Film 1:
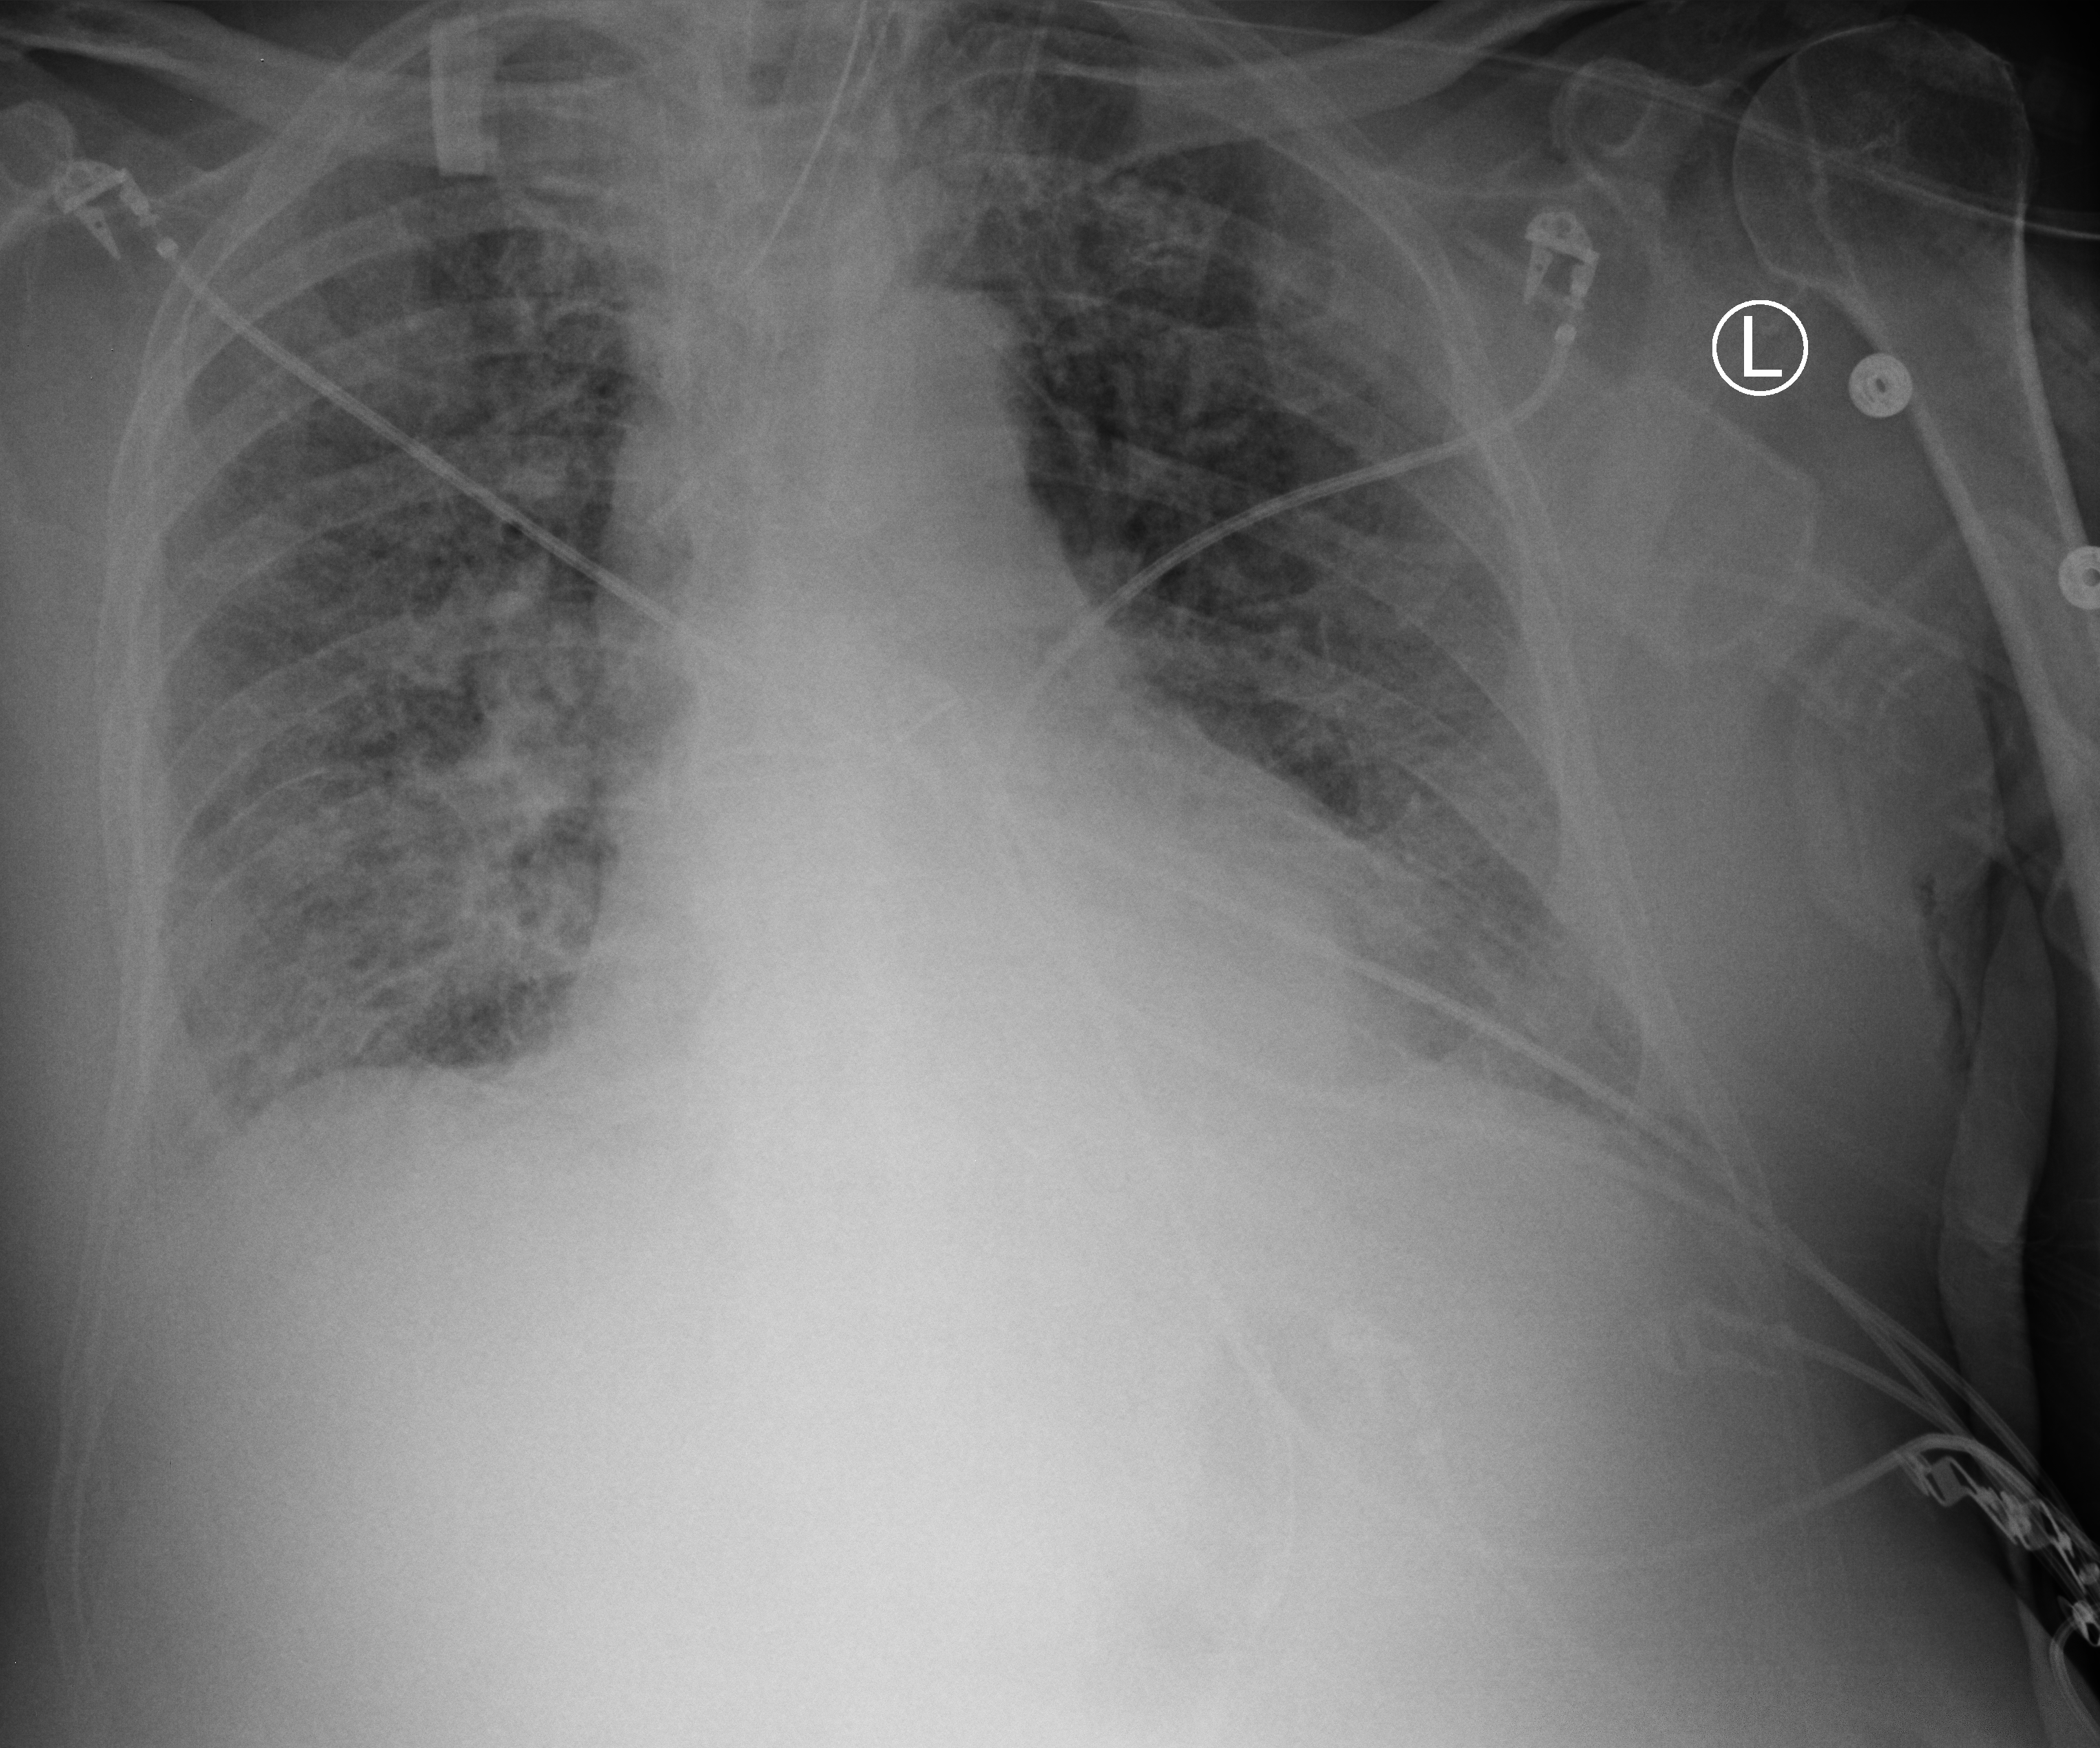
Chest X-ray, frontal view.
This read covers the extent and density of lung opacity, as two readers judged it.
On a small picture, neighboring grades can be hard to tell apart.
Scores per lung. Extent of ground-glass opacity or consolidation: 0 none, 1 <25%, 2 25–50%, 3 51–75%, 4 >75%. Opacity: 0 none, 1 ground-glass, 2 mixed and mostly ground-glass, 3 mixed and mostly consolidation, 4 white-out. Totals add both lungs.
{"reads": [{"right_extent": 3, "right_opacity": 1, "left_extent": 2, "left_opacity": 1}, {"right_extent": 4, "right_opacity": 1, "left_extent": 1, "left_opacity": 1}]}
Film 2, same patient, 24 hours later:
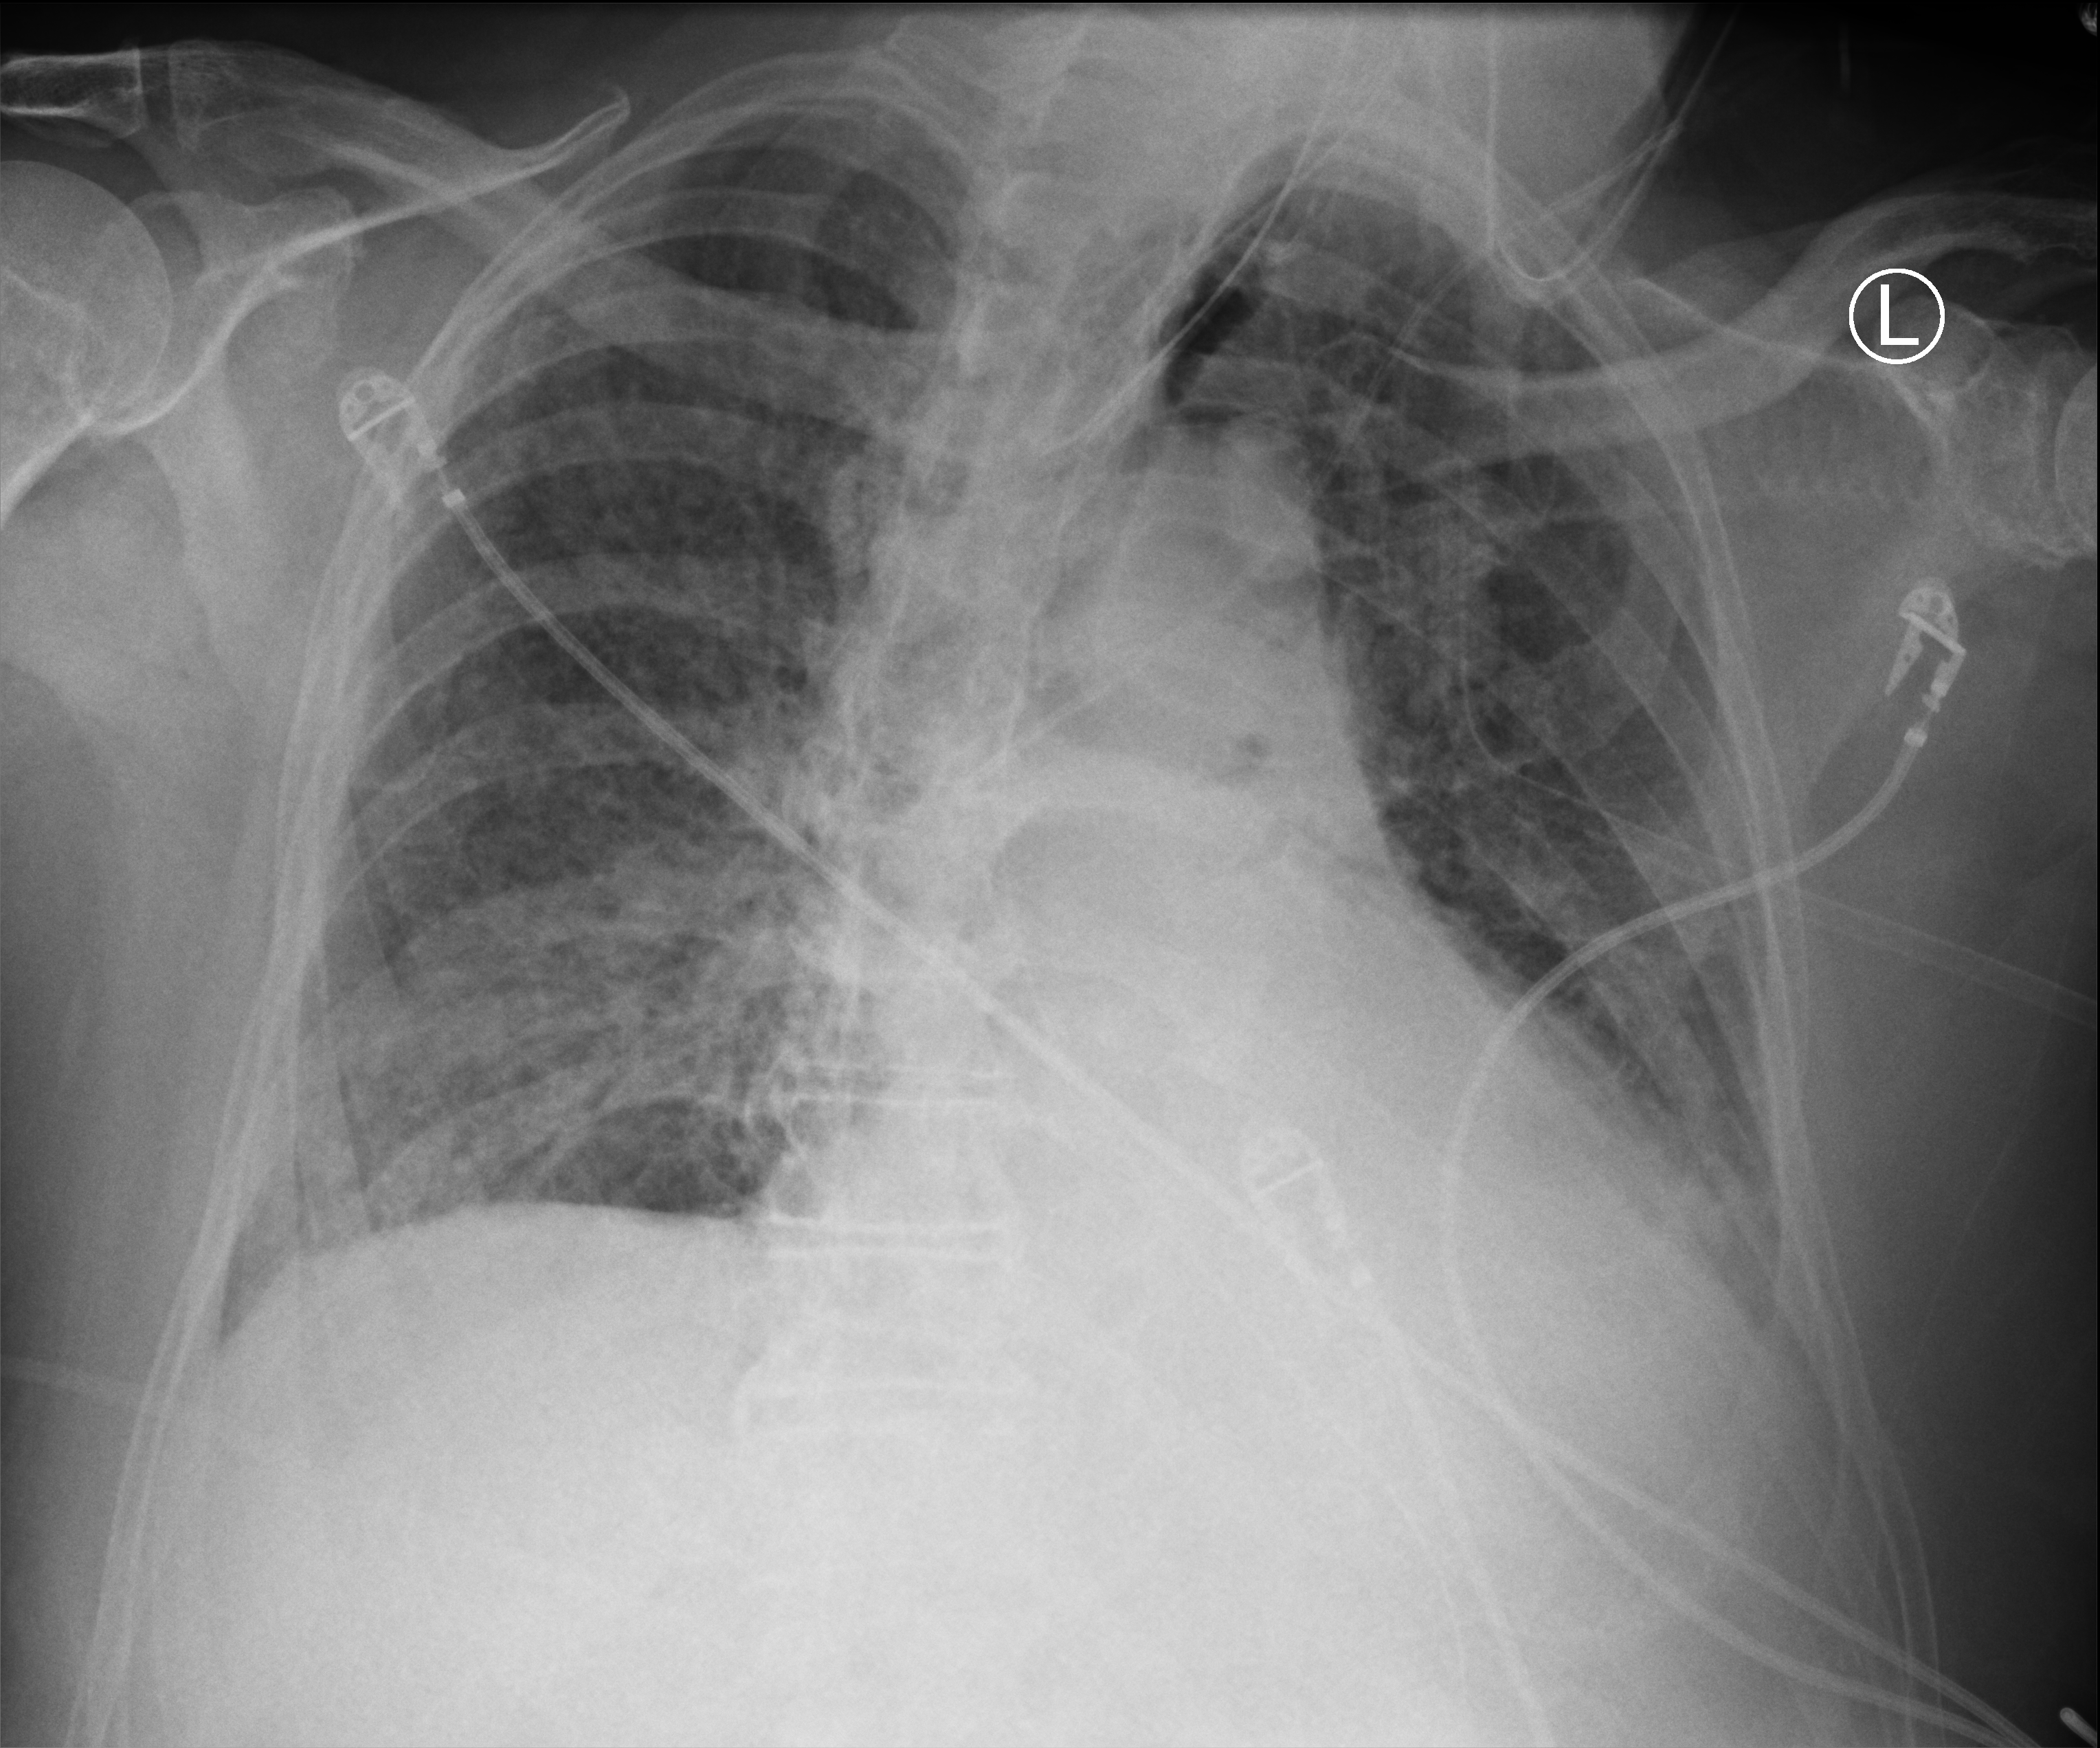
{"reads": [{"right_extent": 2, "right_opacity": 1, "left_extent": 2, "left_opacity": 1}, {"right_extent": 1, "right_opacity": 1, "left_extent": 1, "left_opacity": 2}]}
Mean total extent fell from 5 of 8 on the first film to 3 on the last.